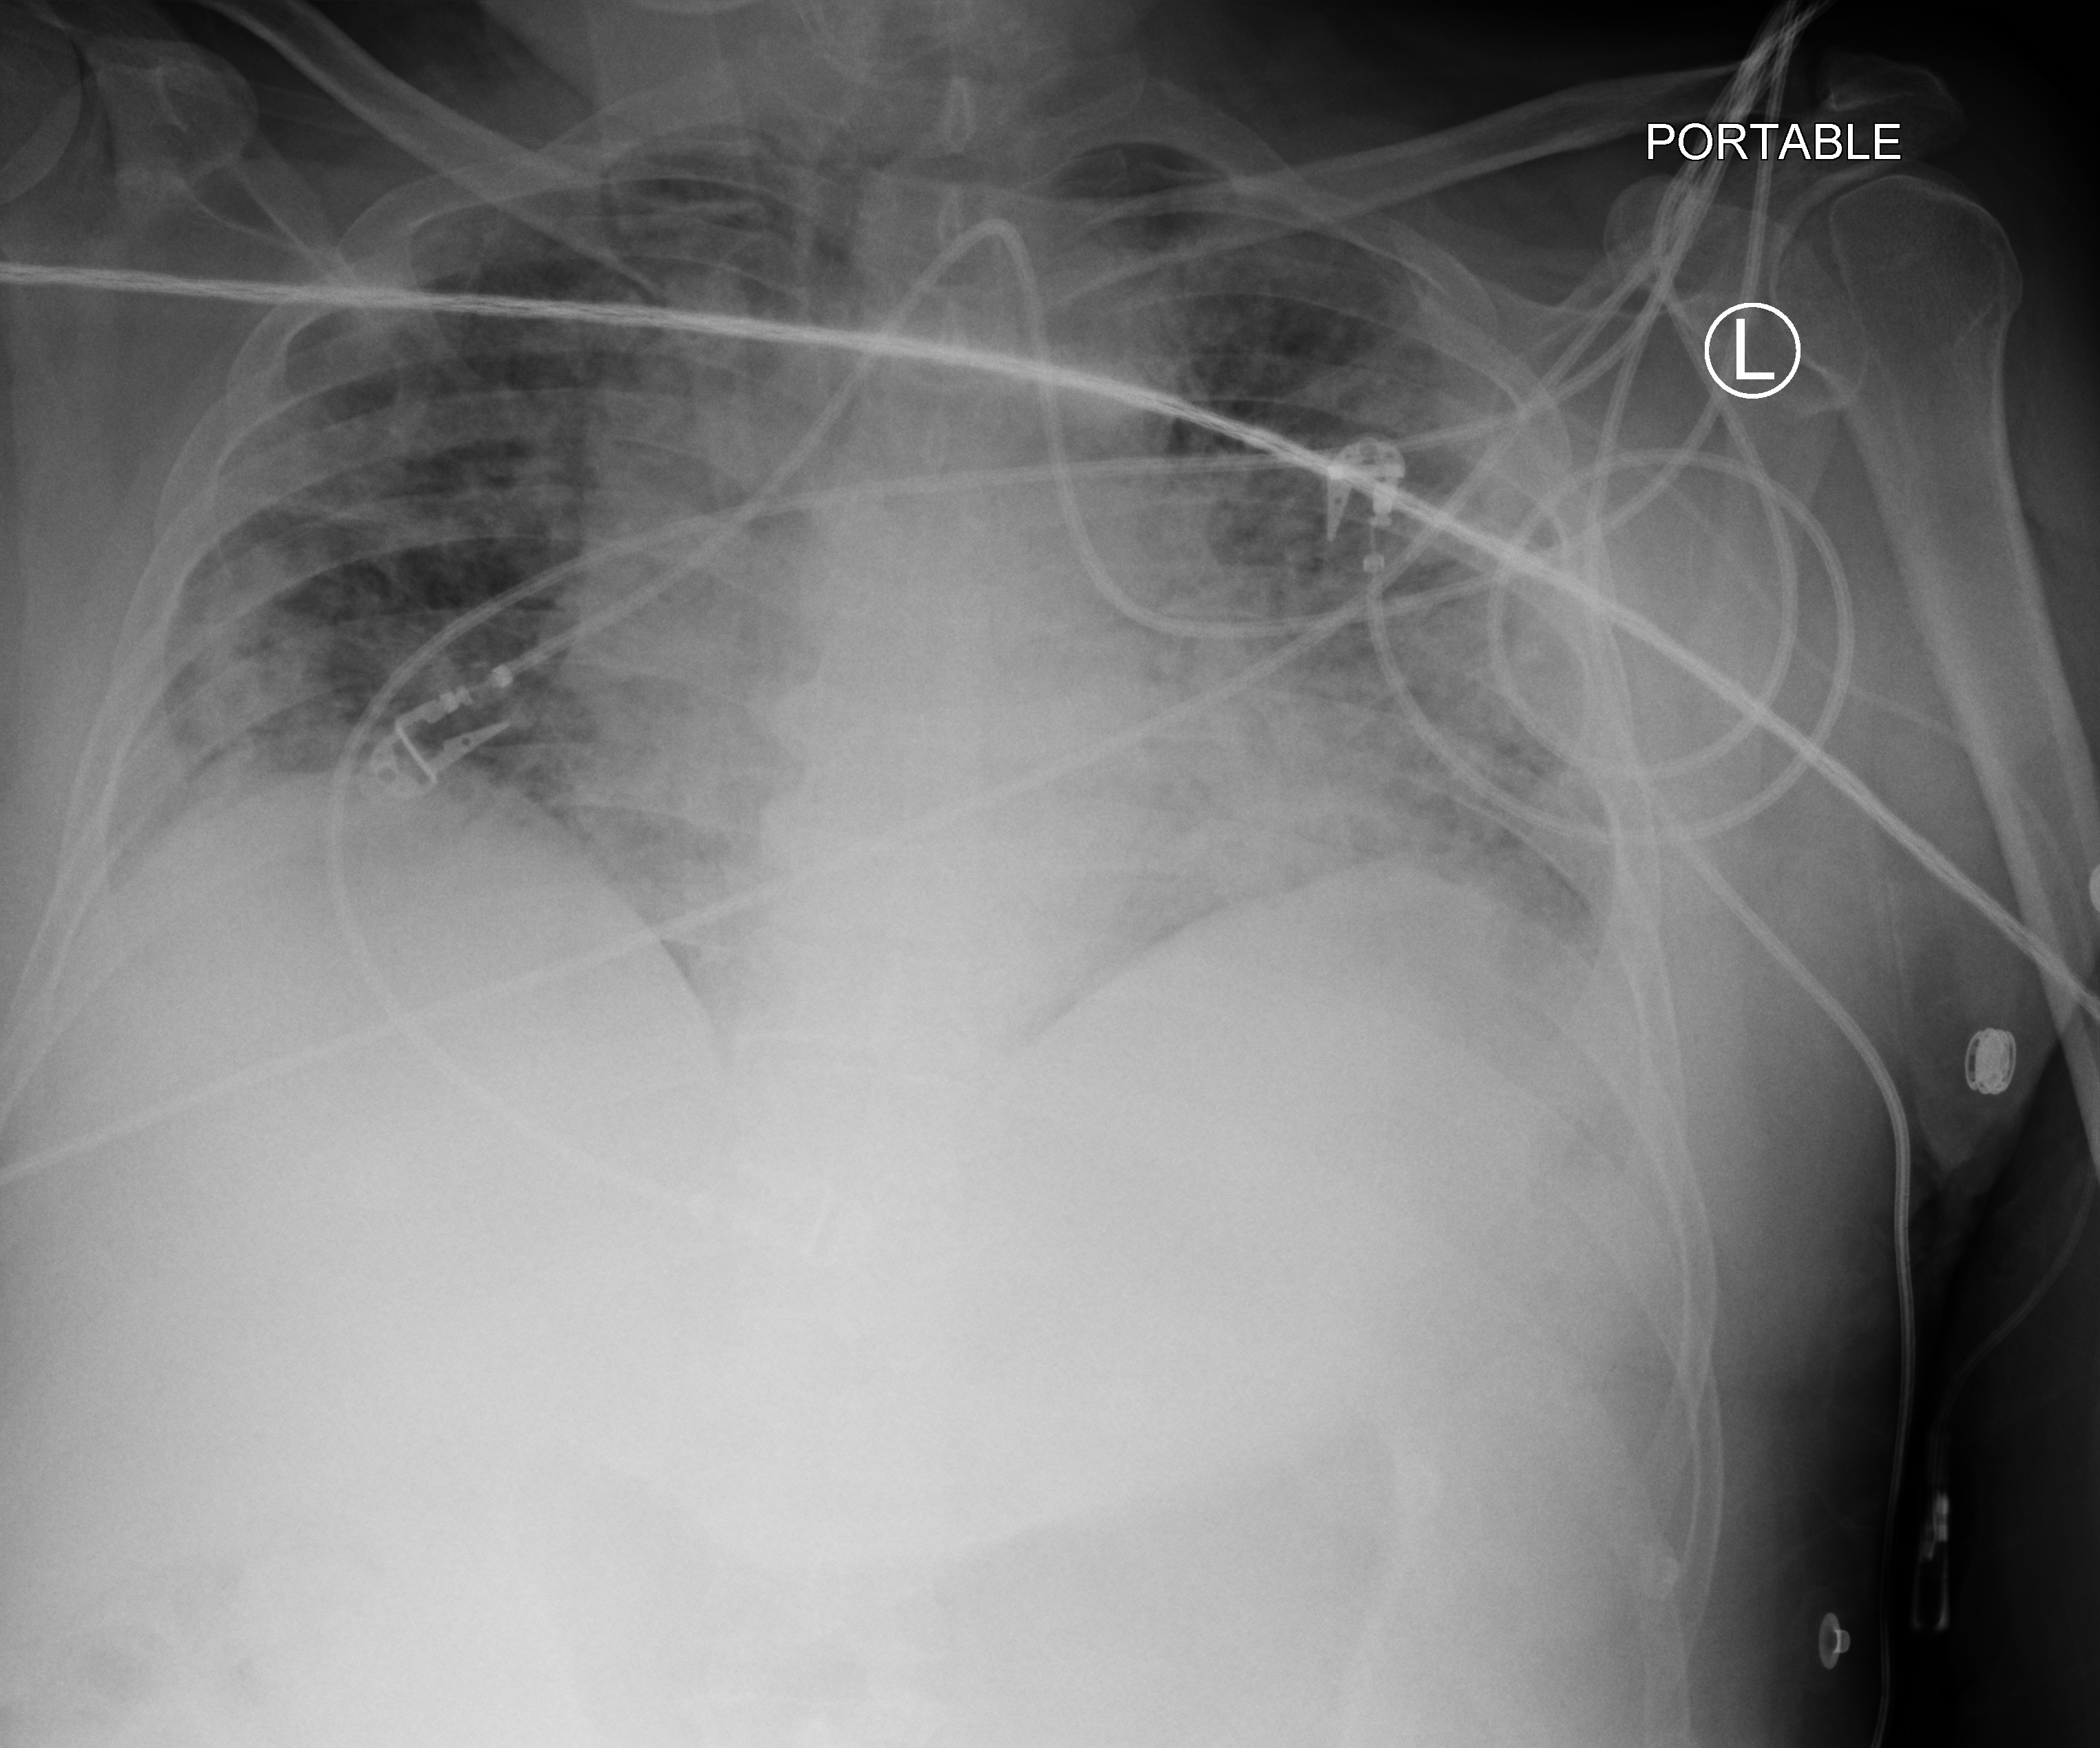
Frontal chest film.
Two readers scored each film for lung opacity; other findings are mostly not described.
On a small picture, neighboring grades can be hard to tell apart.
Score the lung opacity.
Right lung: mixed opacity, mostly ground-glass, involving over 75%. Left lung: mixed opacity, mostly consolidation, involving over 75%.